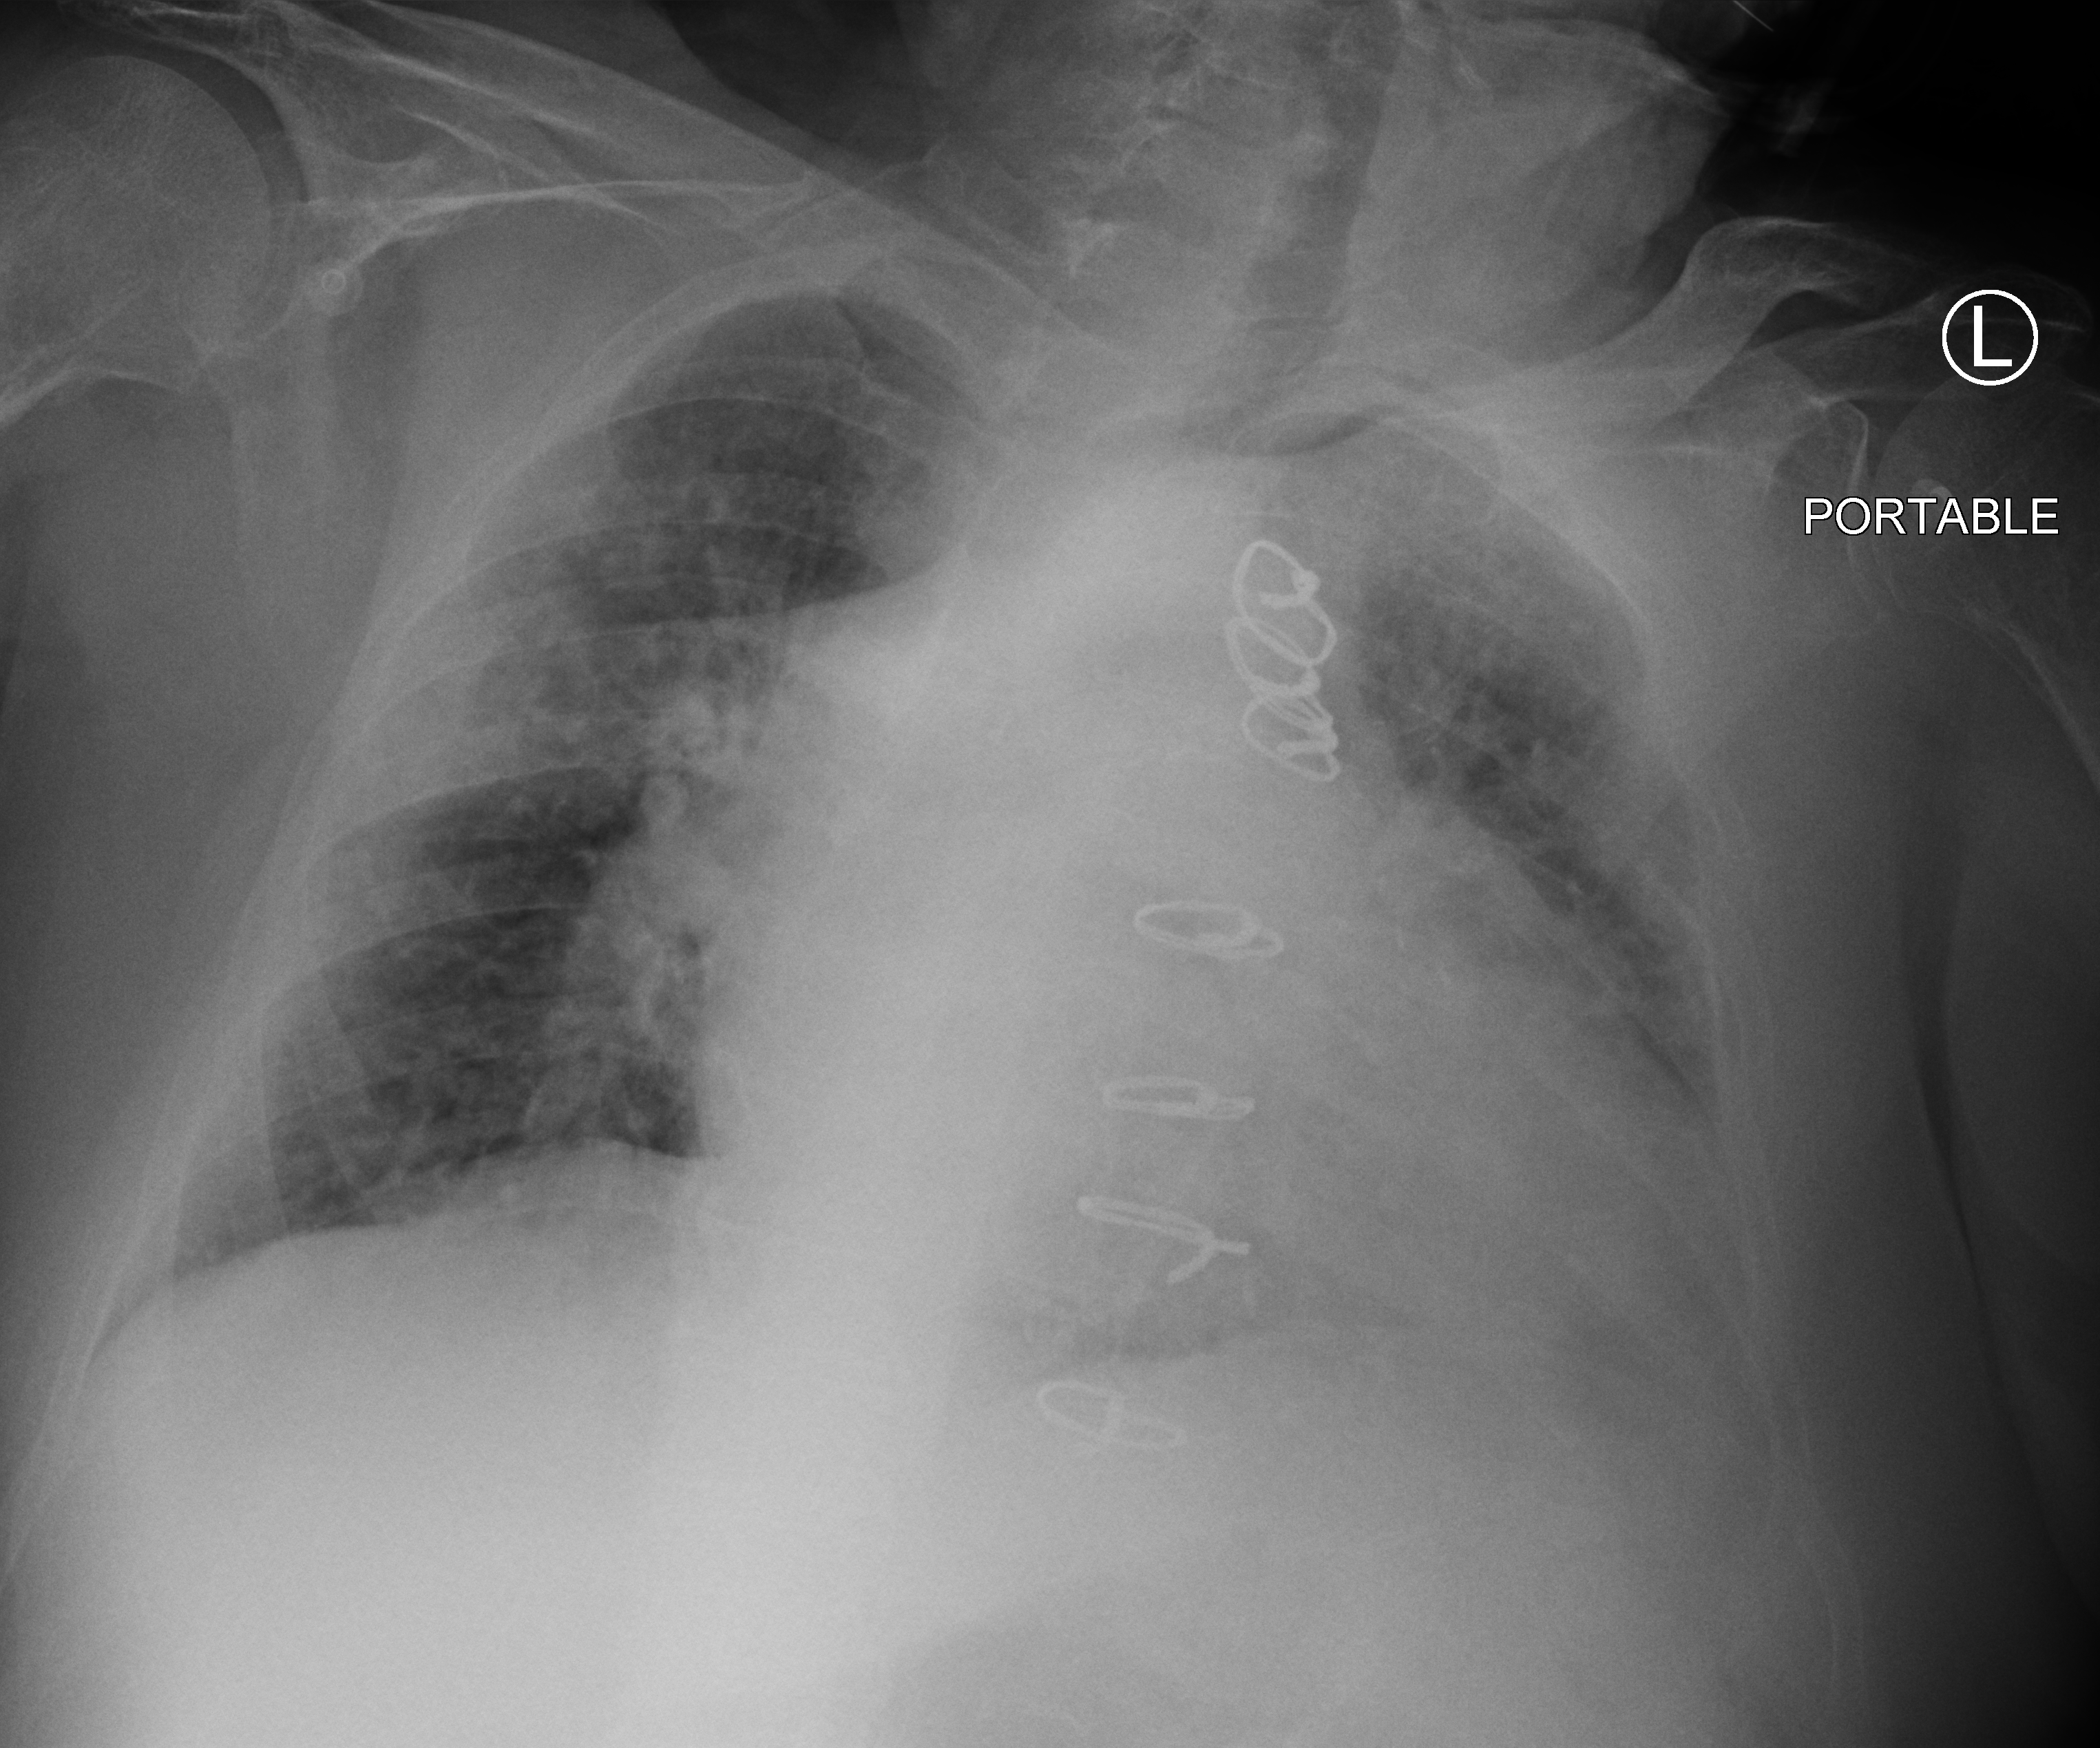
Chest X-ray, frontal view.
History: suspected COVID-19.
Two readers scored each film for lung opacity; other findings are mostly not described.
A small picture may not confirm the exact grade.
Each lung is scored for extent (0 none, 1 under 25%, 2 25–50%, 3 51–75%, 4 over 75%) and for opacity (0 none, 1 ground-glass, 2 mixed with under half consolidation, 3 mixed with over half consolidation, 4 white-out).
Reader 1: extent right 2, left 2 (total 4); opacity right 2, left 2 (total 4).
Reader 2: extent right 1, left 1 (total 2); opacity right 1, left 1 (total 2).